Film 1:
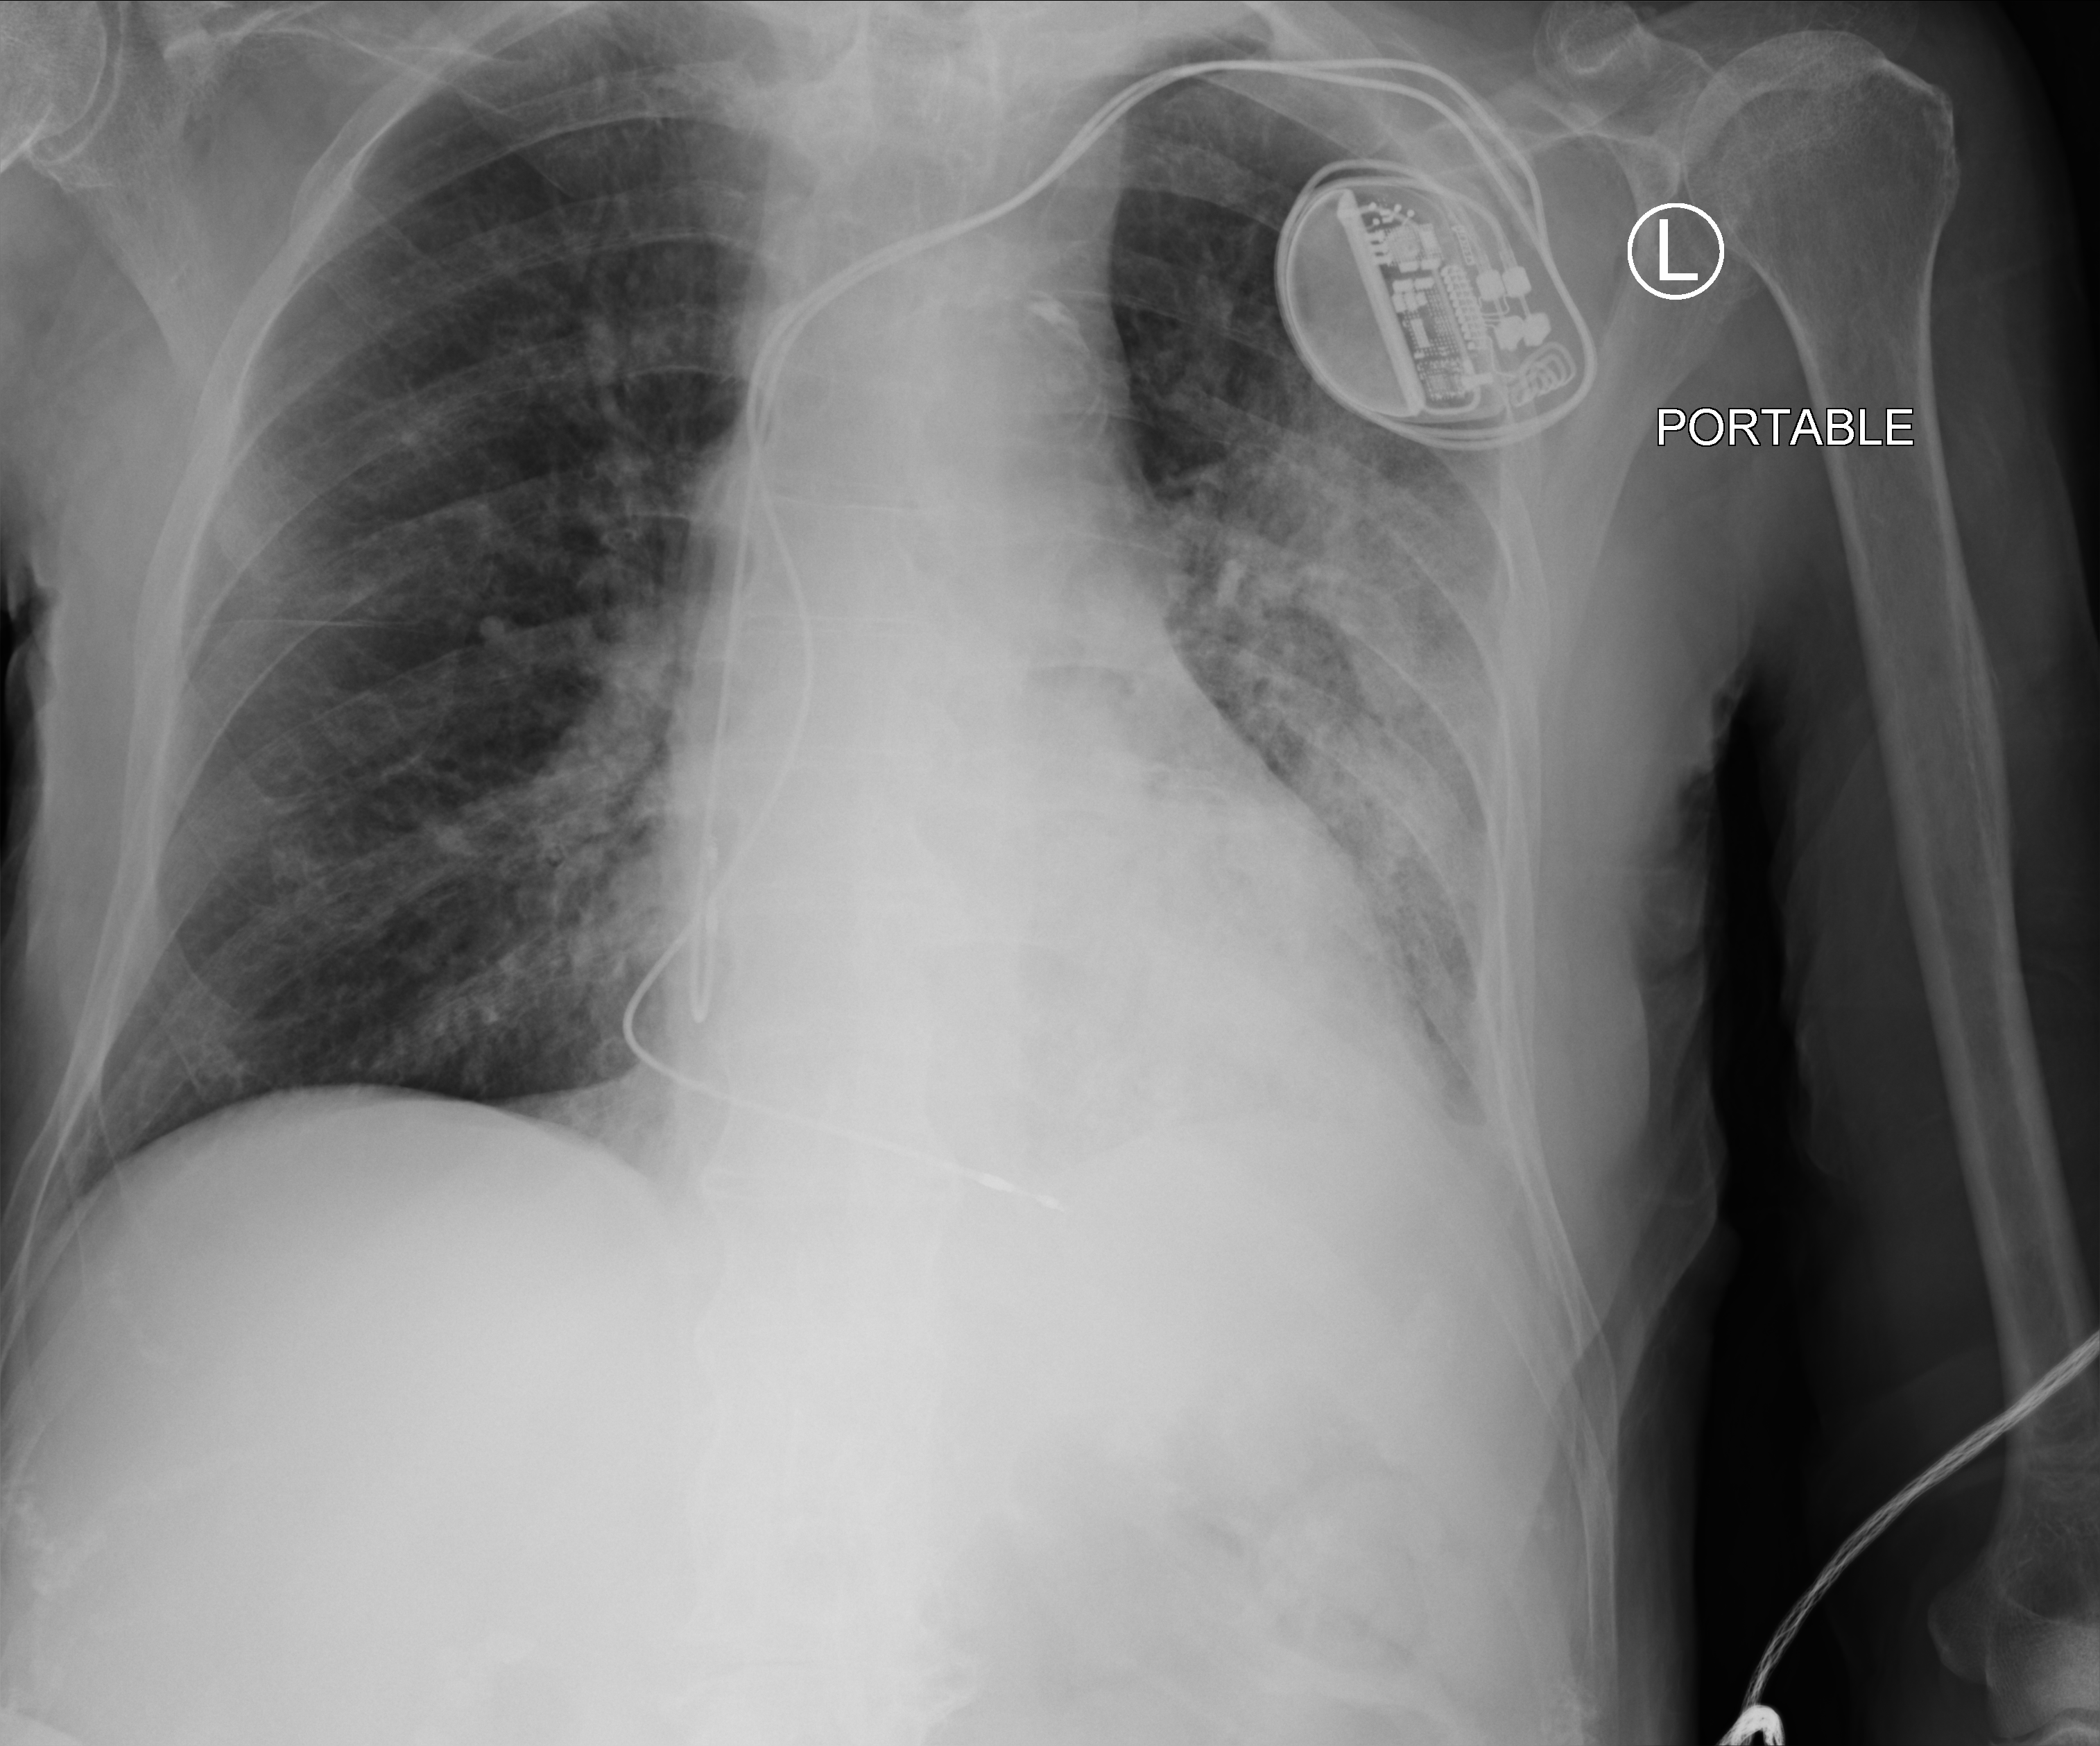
Chest X-ray, frontal view.
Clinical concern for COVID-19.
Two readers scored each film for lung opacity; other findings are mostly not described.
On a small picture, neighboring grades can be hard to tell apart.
Right lung: clear to one reader; mixed opacity, mostly ground-glass involving under 25% to the other. Left lung: mixed opacity, mostly consolidation, involving 51–75%.
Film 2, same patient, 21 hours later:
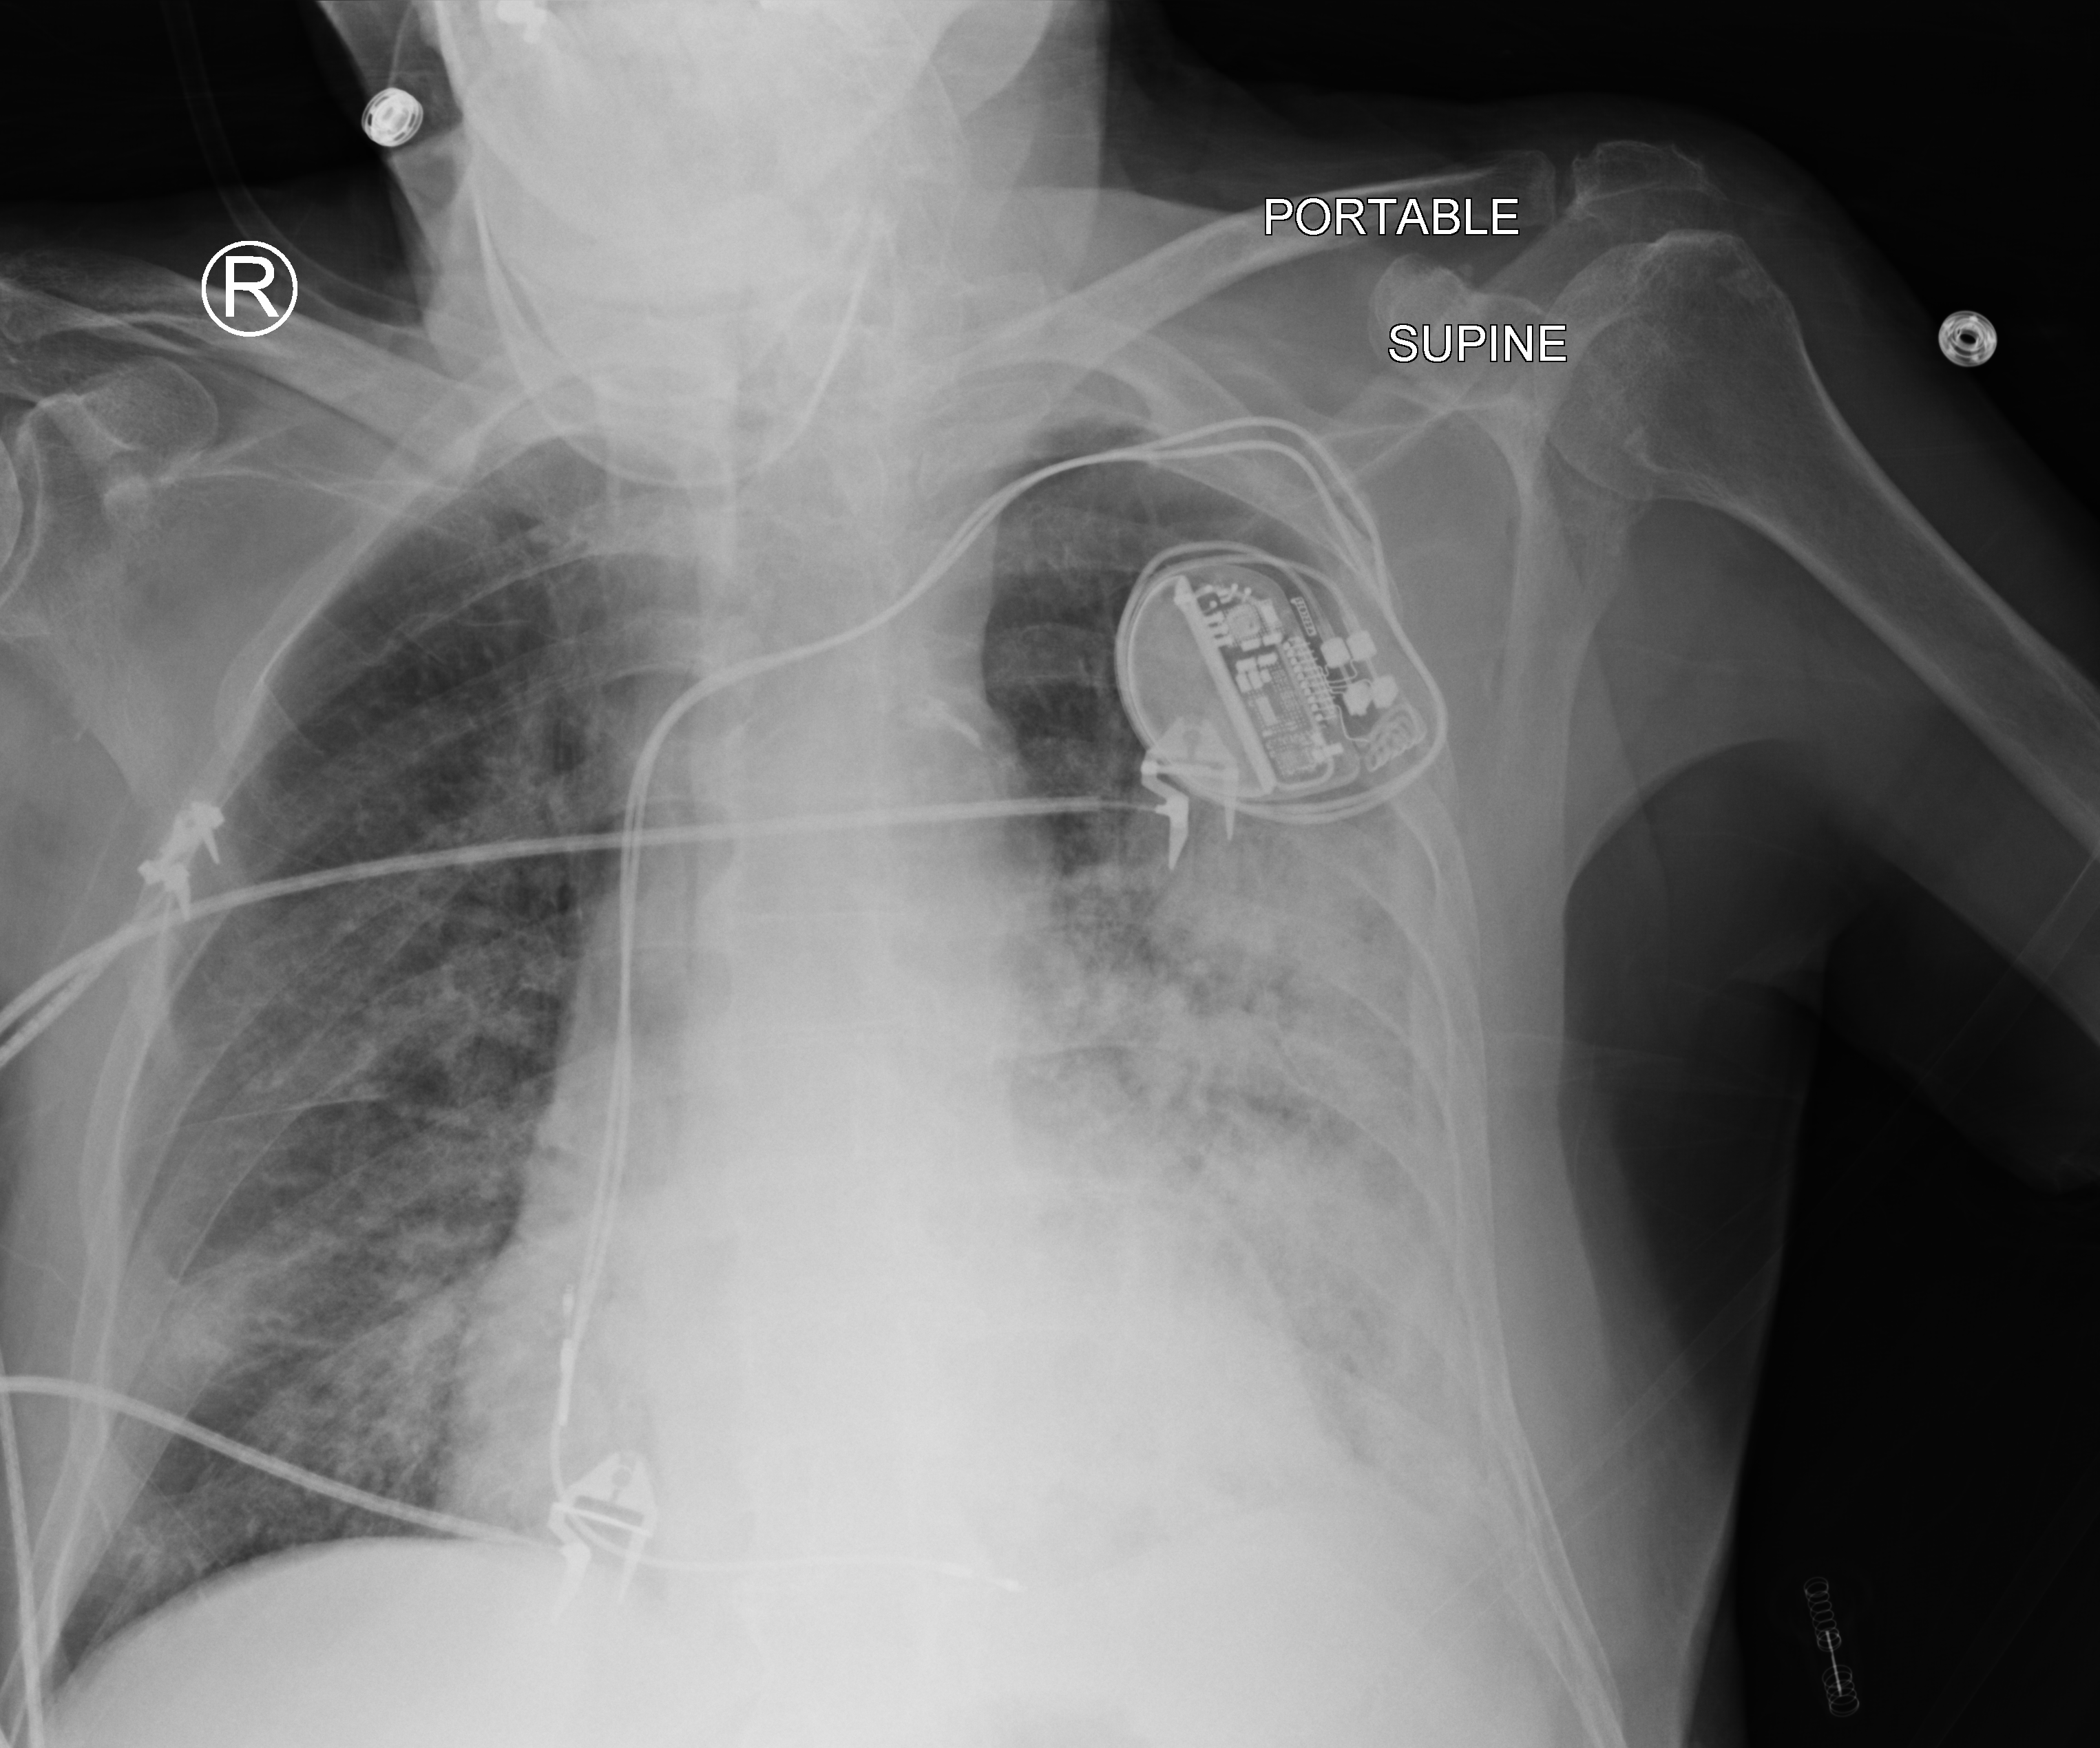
Right lung: one reader saw mixed opacity, mostly ground-glass, involving 25–50%; the other saw mixed opacity, mostly consolidation, involving 25–50%. Left lung: mixed opacity, mostly consolidation, involving 51–100% (readers differ).
Mean total extent rose from 3.5 of 8 on the first film to 5.5 on the last.